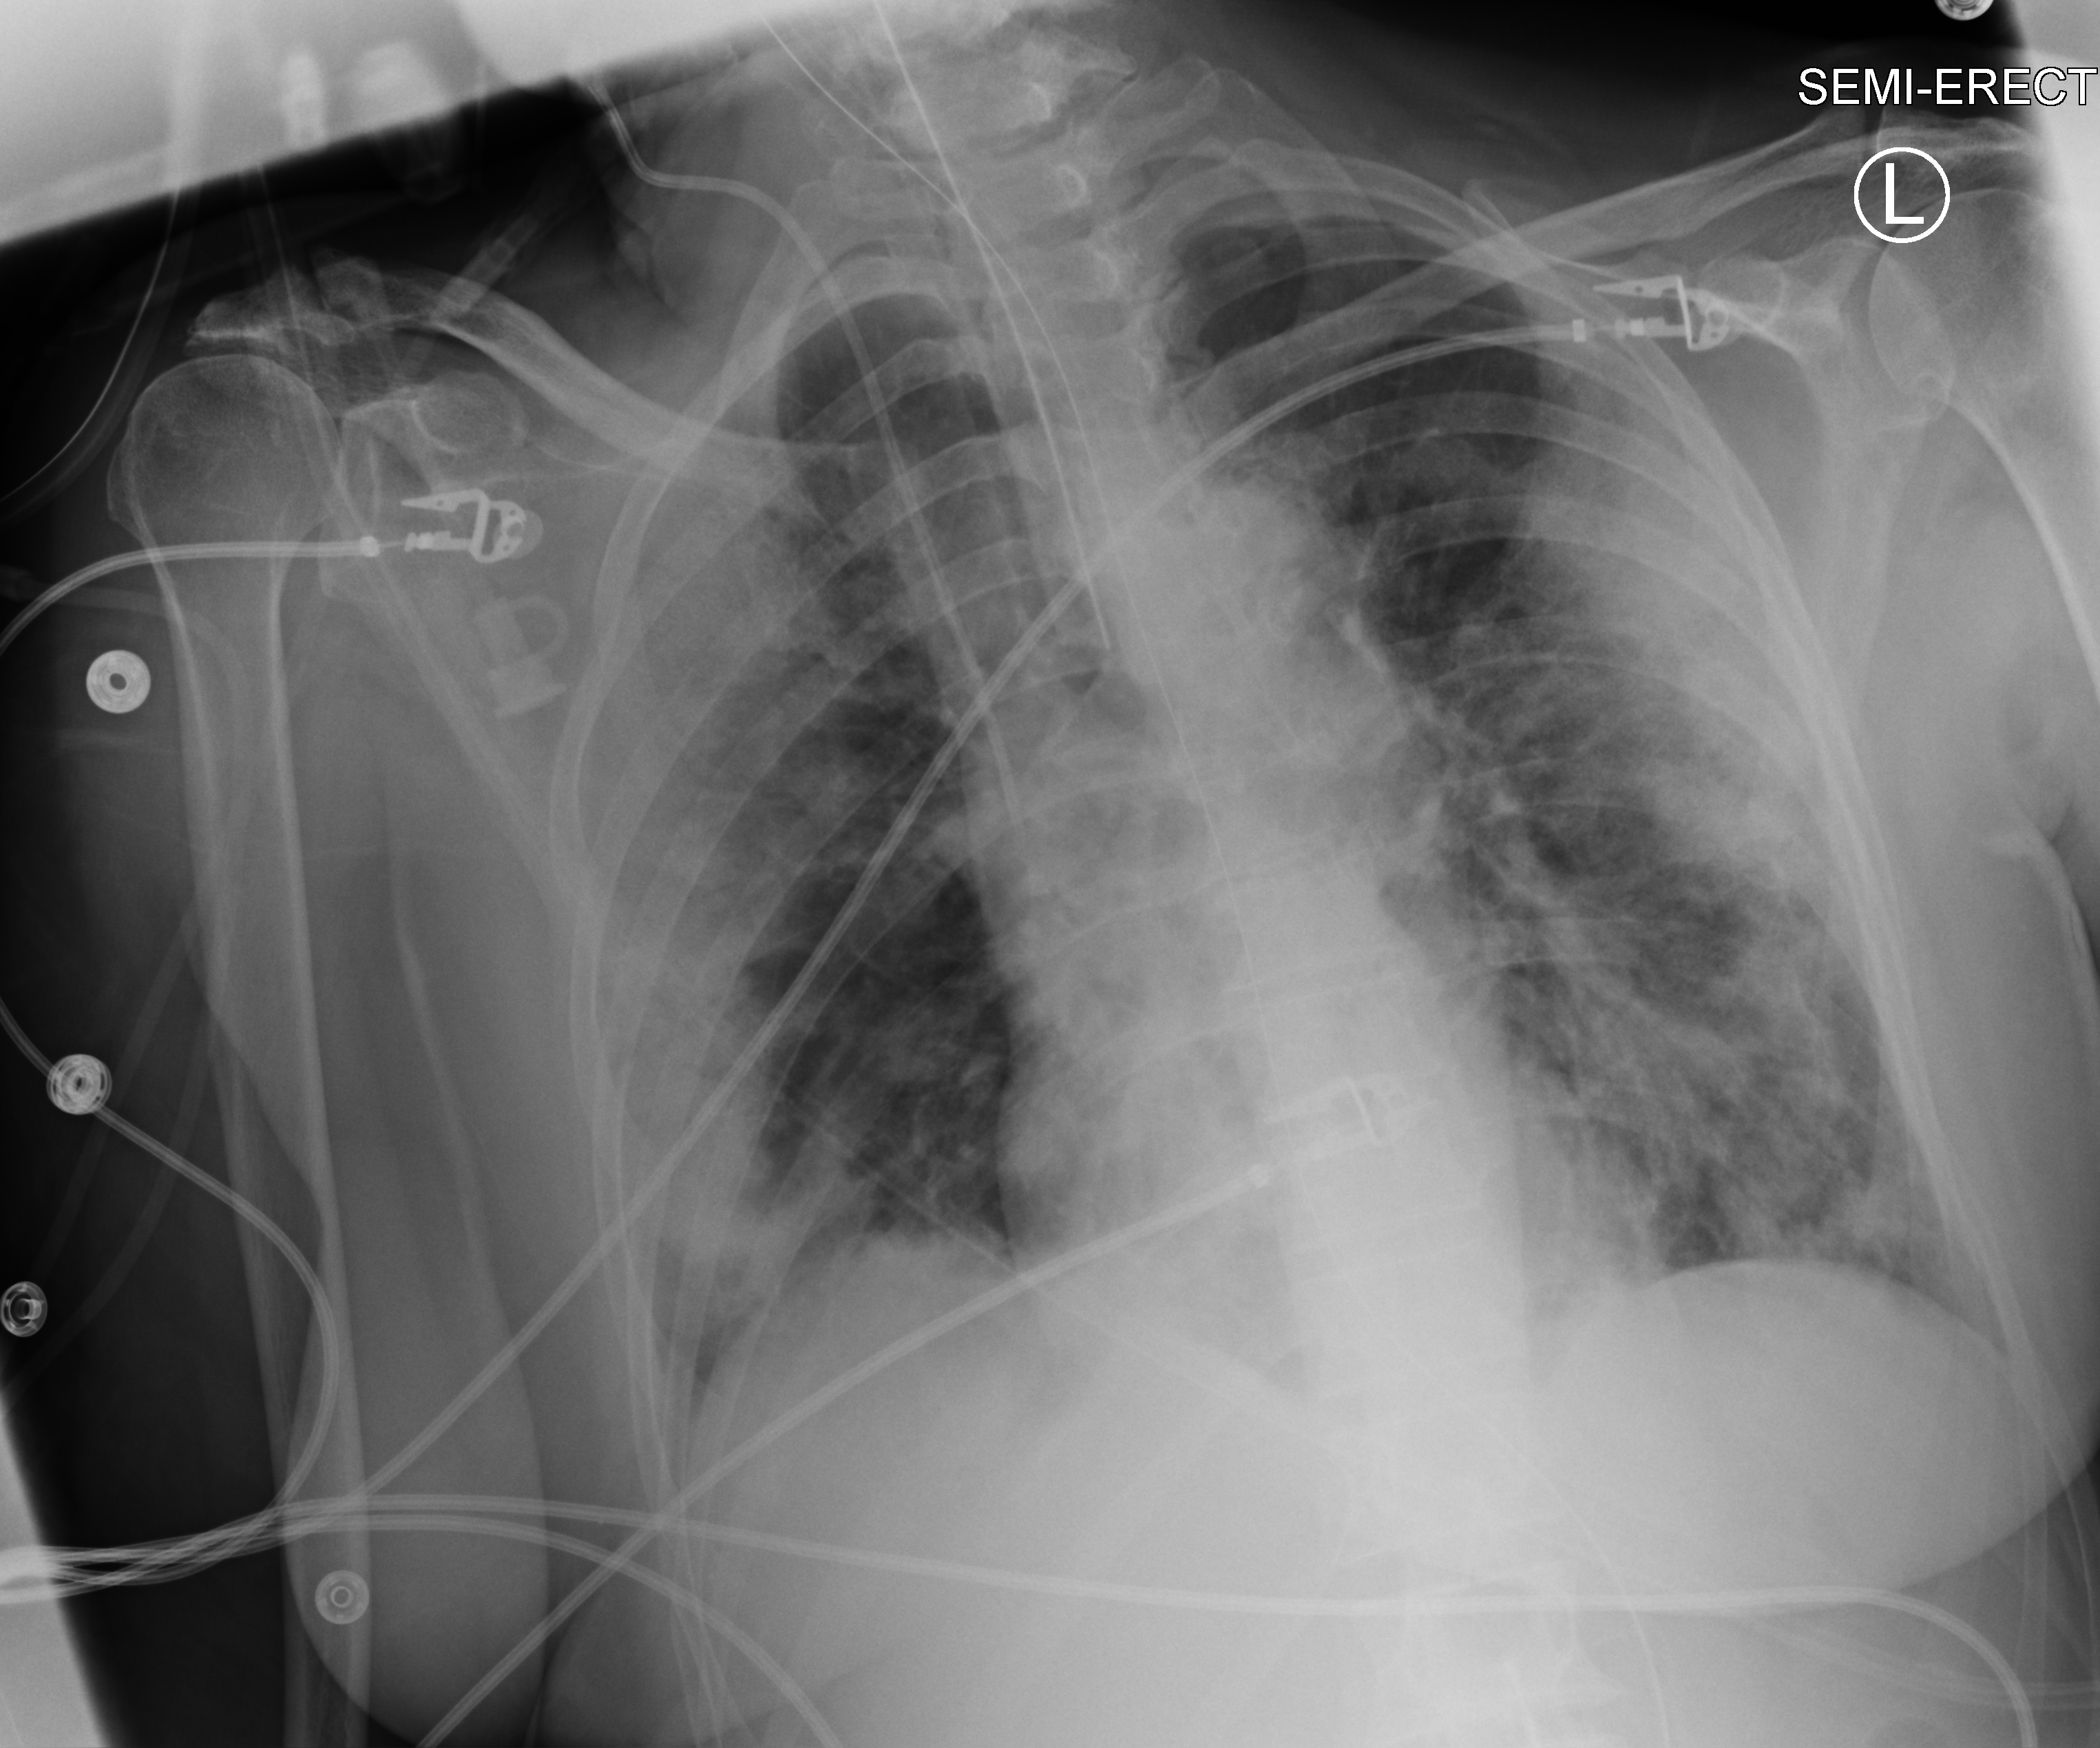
Frontal chest radiograph.
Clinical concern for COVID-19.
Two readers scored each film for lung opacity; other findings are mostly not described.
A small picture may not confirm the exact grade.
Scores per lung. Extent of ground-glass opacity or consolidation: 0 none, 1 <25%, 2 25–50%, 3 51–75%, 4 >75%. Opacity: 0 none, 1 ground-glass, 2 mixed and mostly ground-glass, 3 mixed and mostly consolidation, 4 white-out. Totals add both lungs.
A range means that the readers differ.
Right lung extent 3–4, opacity 3; left lung extent 3, opacity 2–3. Mean totals: extent 6.5 of 8, opacity 5.5 of 8.